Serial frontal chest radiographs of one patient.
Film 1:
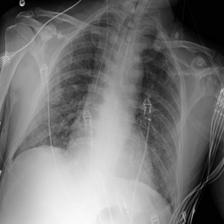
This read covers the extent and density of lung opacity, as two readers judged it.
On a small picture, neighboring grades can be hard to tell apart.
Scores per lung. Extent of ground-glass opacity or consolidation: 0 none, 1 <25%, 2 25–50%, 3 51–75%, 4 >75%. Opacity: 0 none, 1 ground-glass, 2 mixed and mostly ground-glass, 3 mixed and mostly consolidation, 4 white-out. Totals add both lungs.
{"reads": [{"right_extent": 2, "right_opacity": 1, "left_extent": 1, "left_opacity": 1}, {"right_extent": 3, "right_opacity": 2, "left_extent": 2, "left_opacity": 2}]}
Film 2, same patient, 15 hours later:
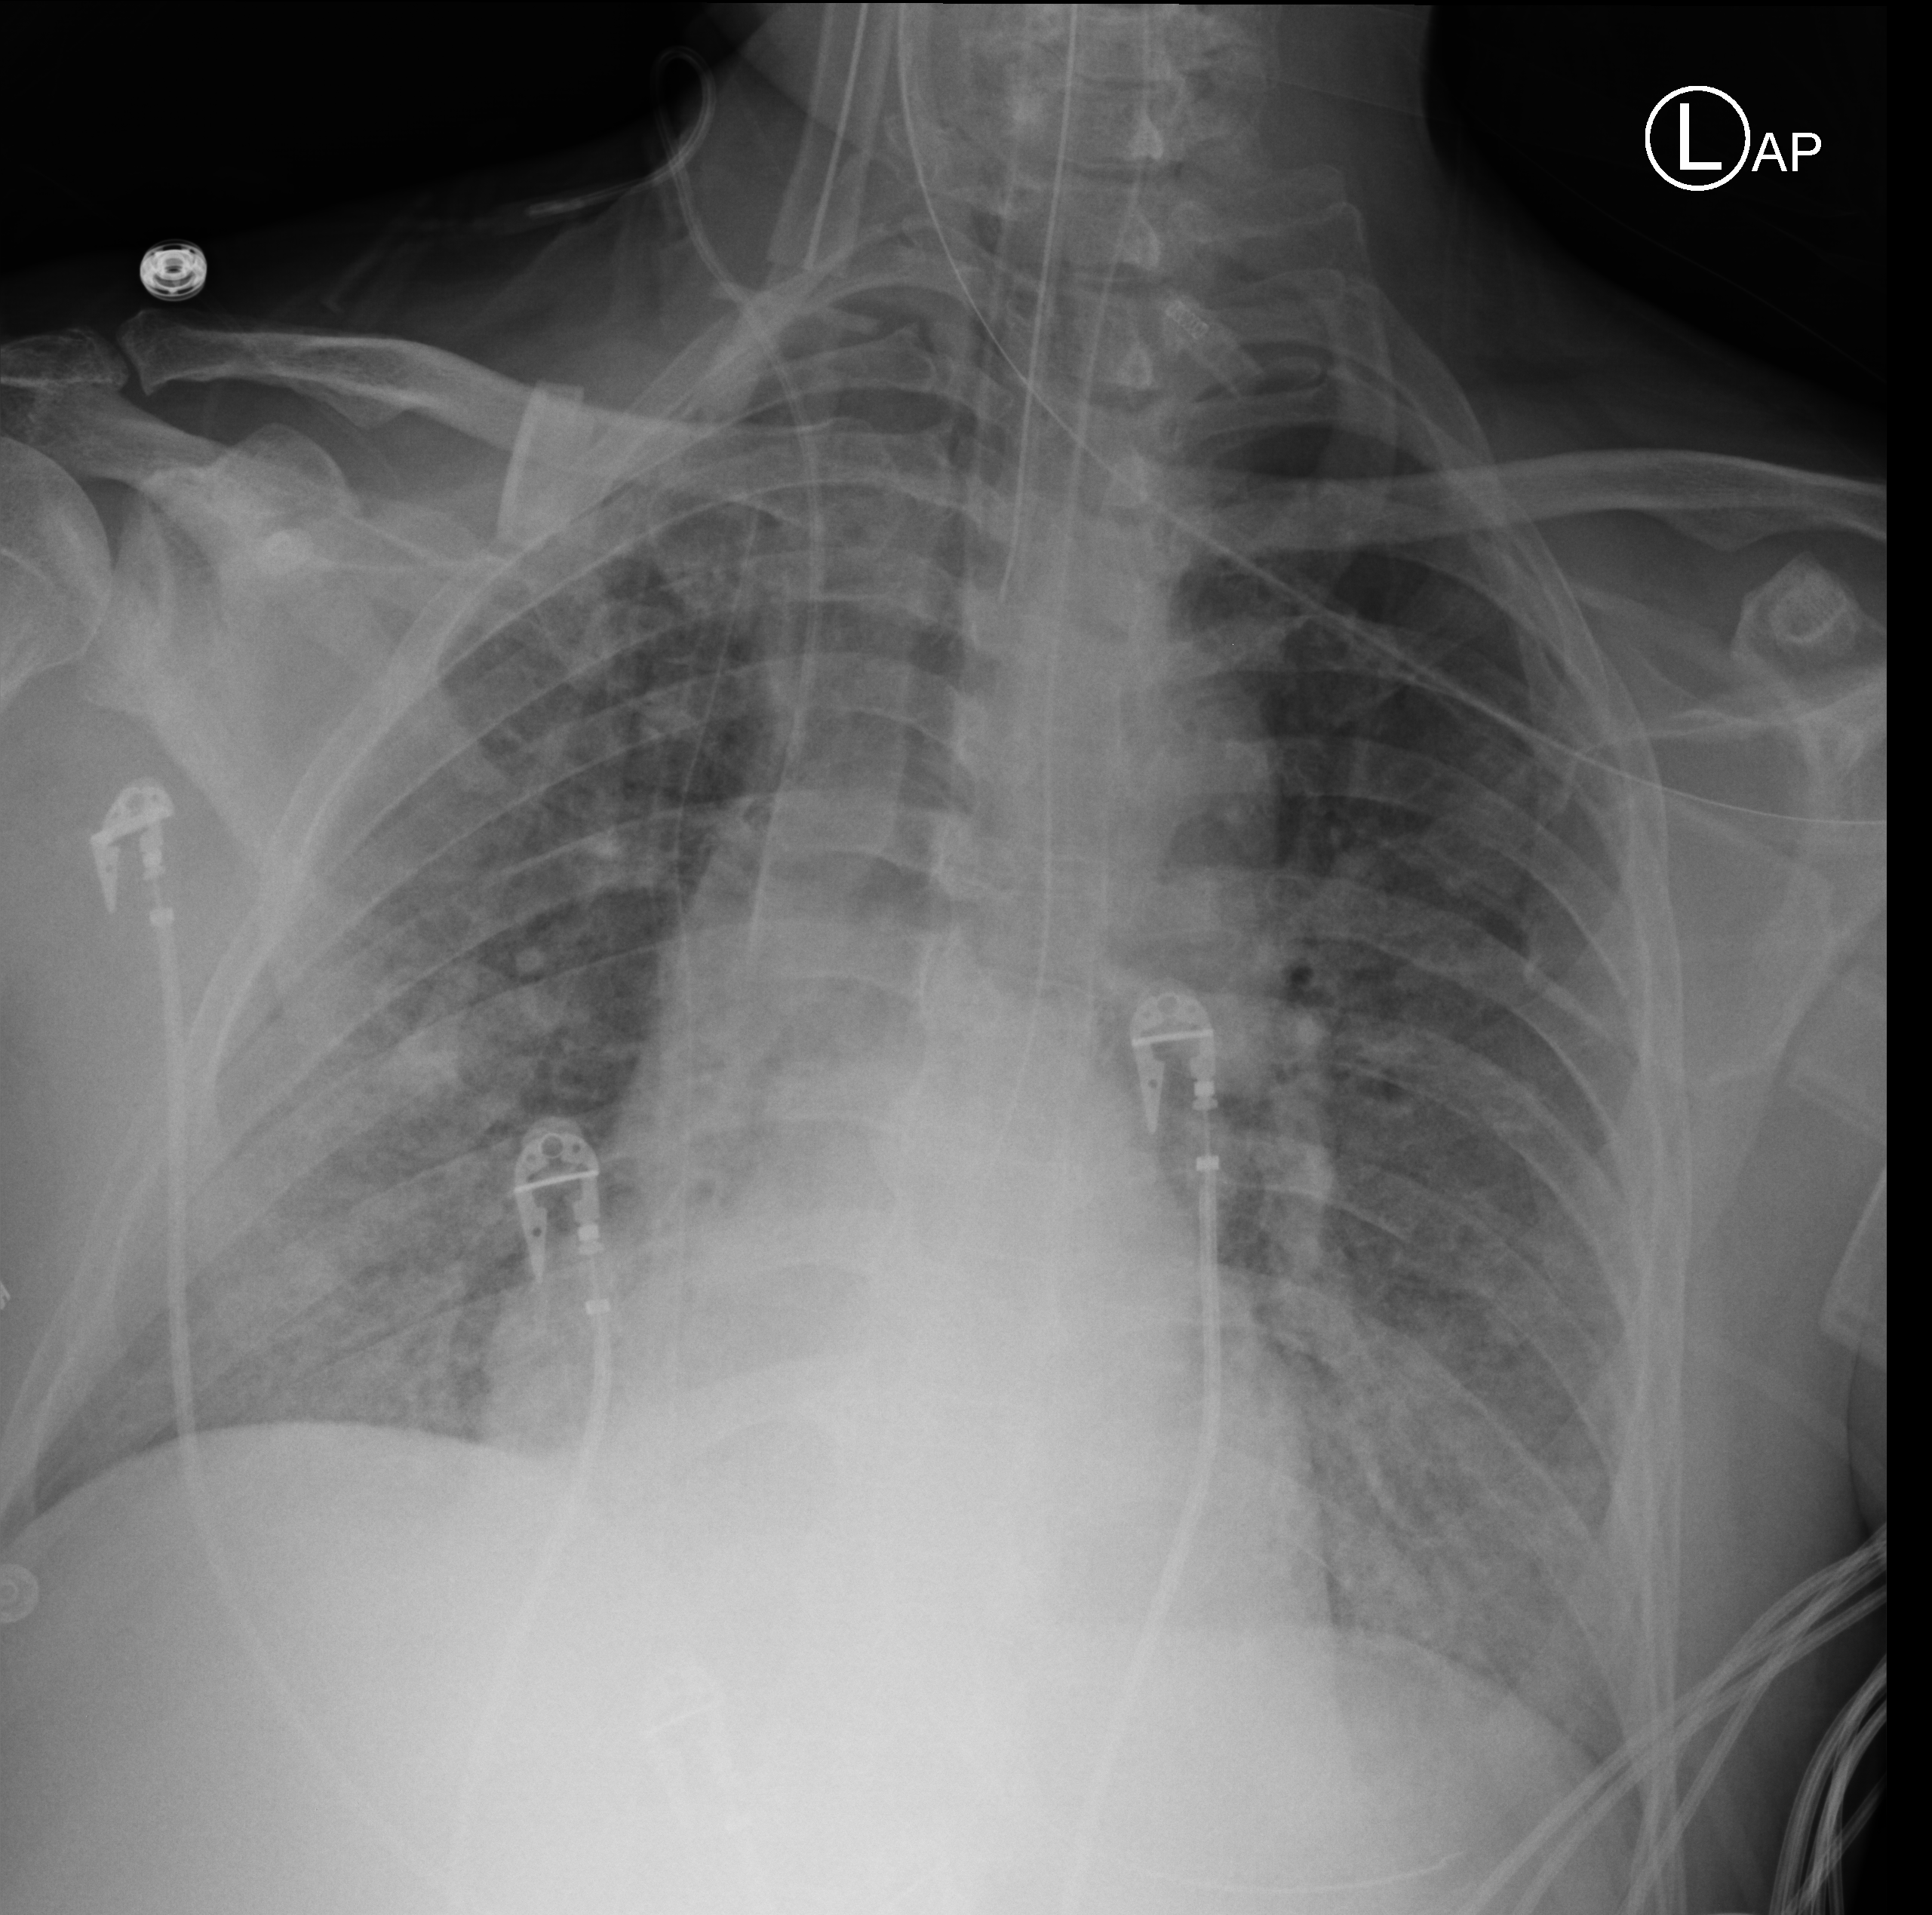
{"reads": [{"right_extent": 2, "right_opacity": 2, "left_extent": 2, "left_opacity": 2}, {"right_extent": 3, "right_opacity": 2, "left_extent": 2, "left_opacity": 2}]}
Mean total extent rose from 4 of 8 on the first film to 4.5 on the last.